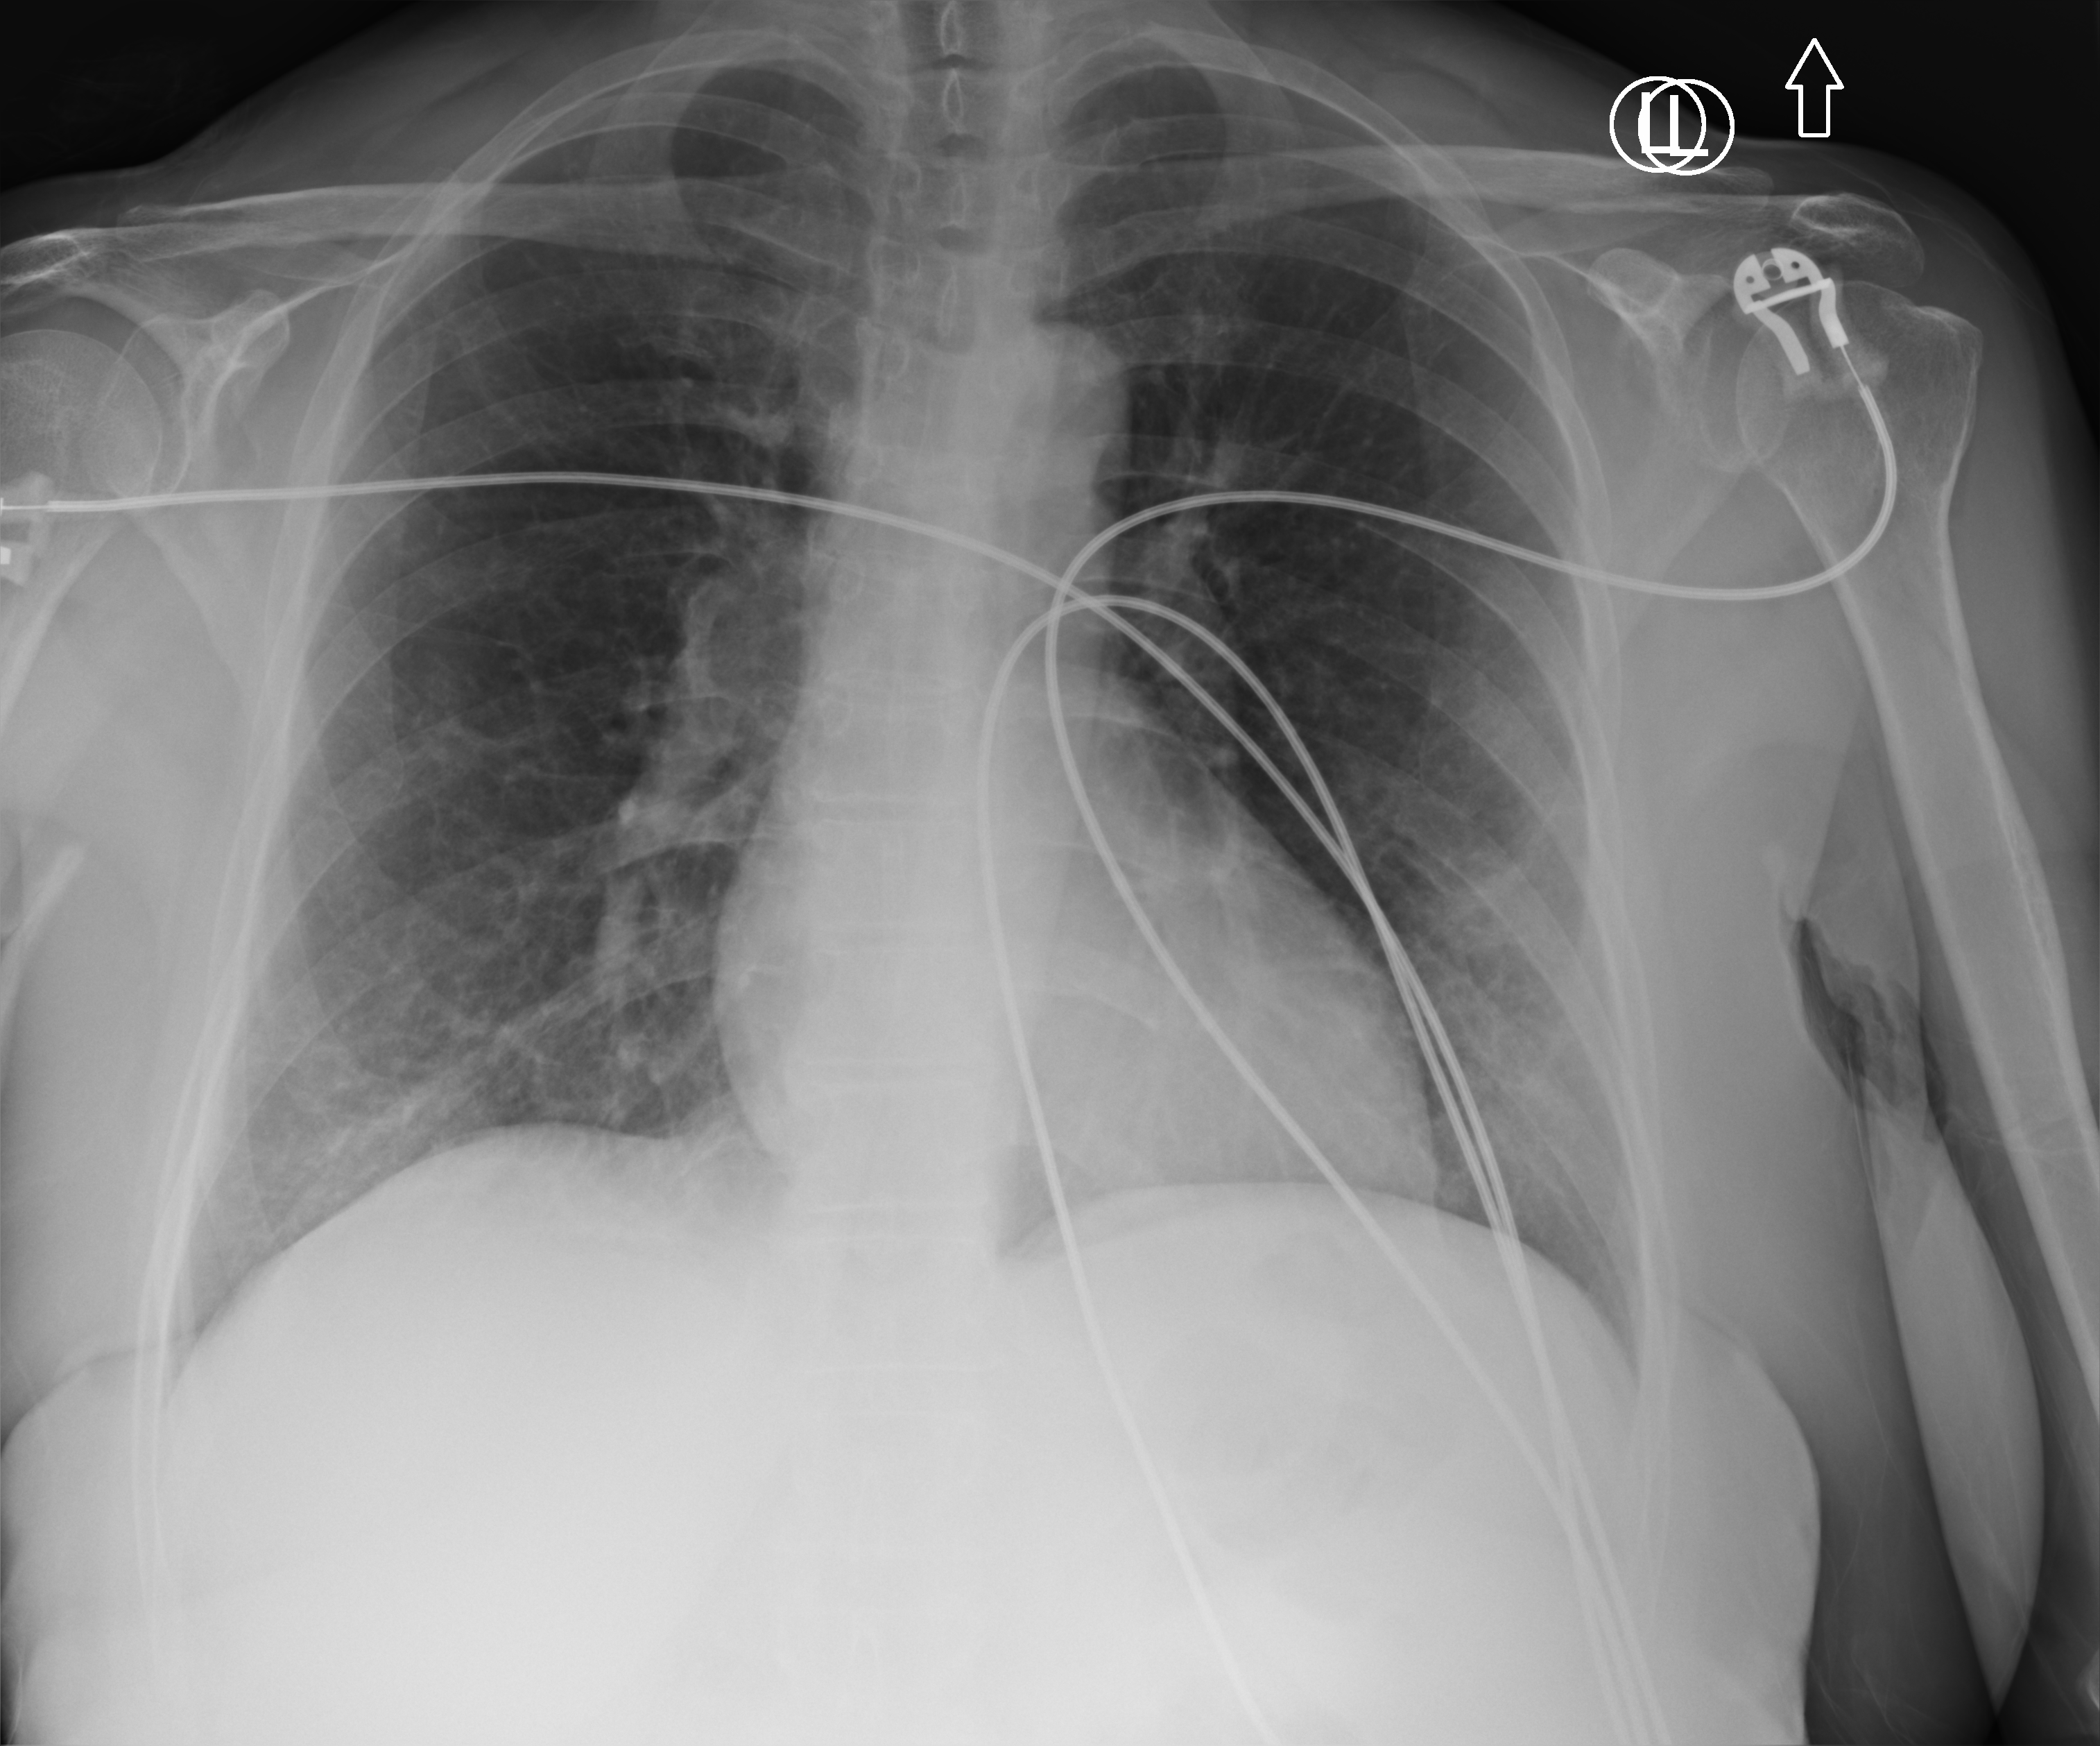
Chest X-ray, frontal view.
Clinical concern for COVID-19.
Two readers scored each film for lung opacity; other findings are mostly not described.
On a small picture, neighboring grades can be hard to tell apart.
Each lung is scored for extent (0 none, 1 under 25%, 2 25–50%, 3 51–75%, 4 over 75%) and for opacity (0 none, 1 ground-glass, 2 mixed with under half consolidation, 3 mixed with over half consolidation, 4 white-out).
Reader 1: extent right 1, left 1 (total 2); opacity right 1, left 1 (total 2).
Reader 2: extent right 1, left 2 (total 3); opacity right 1, left 1 (total 2).